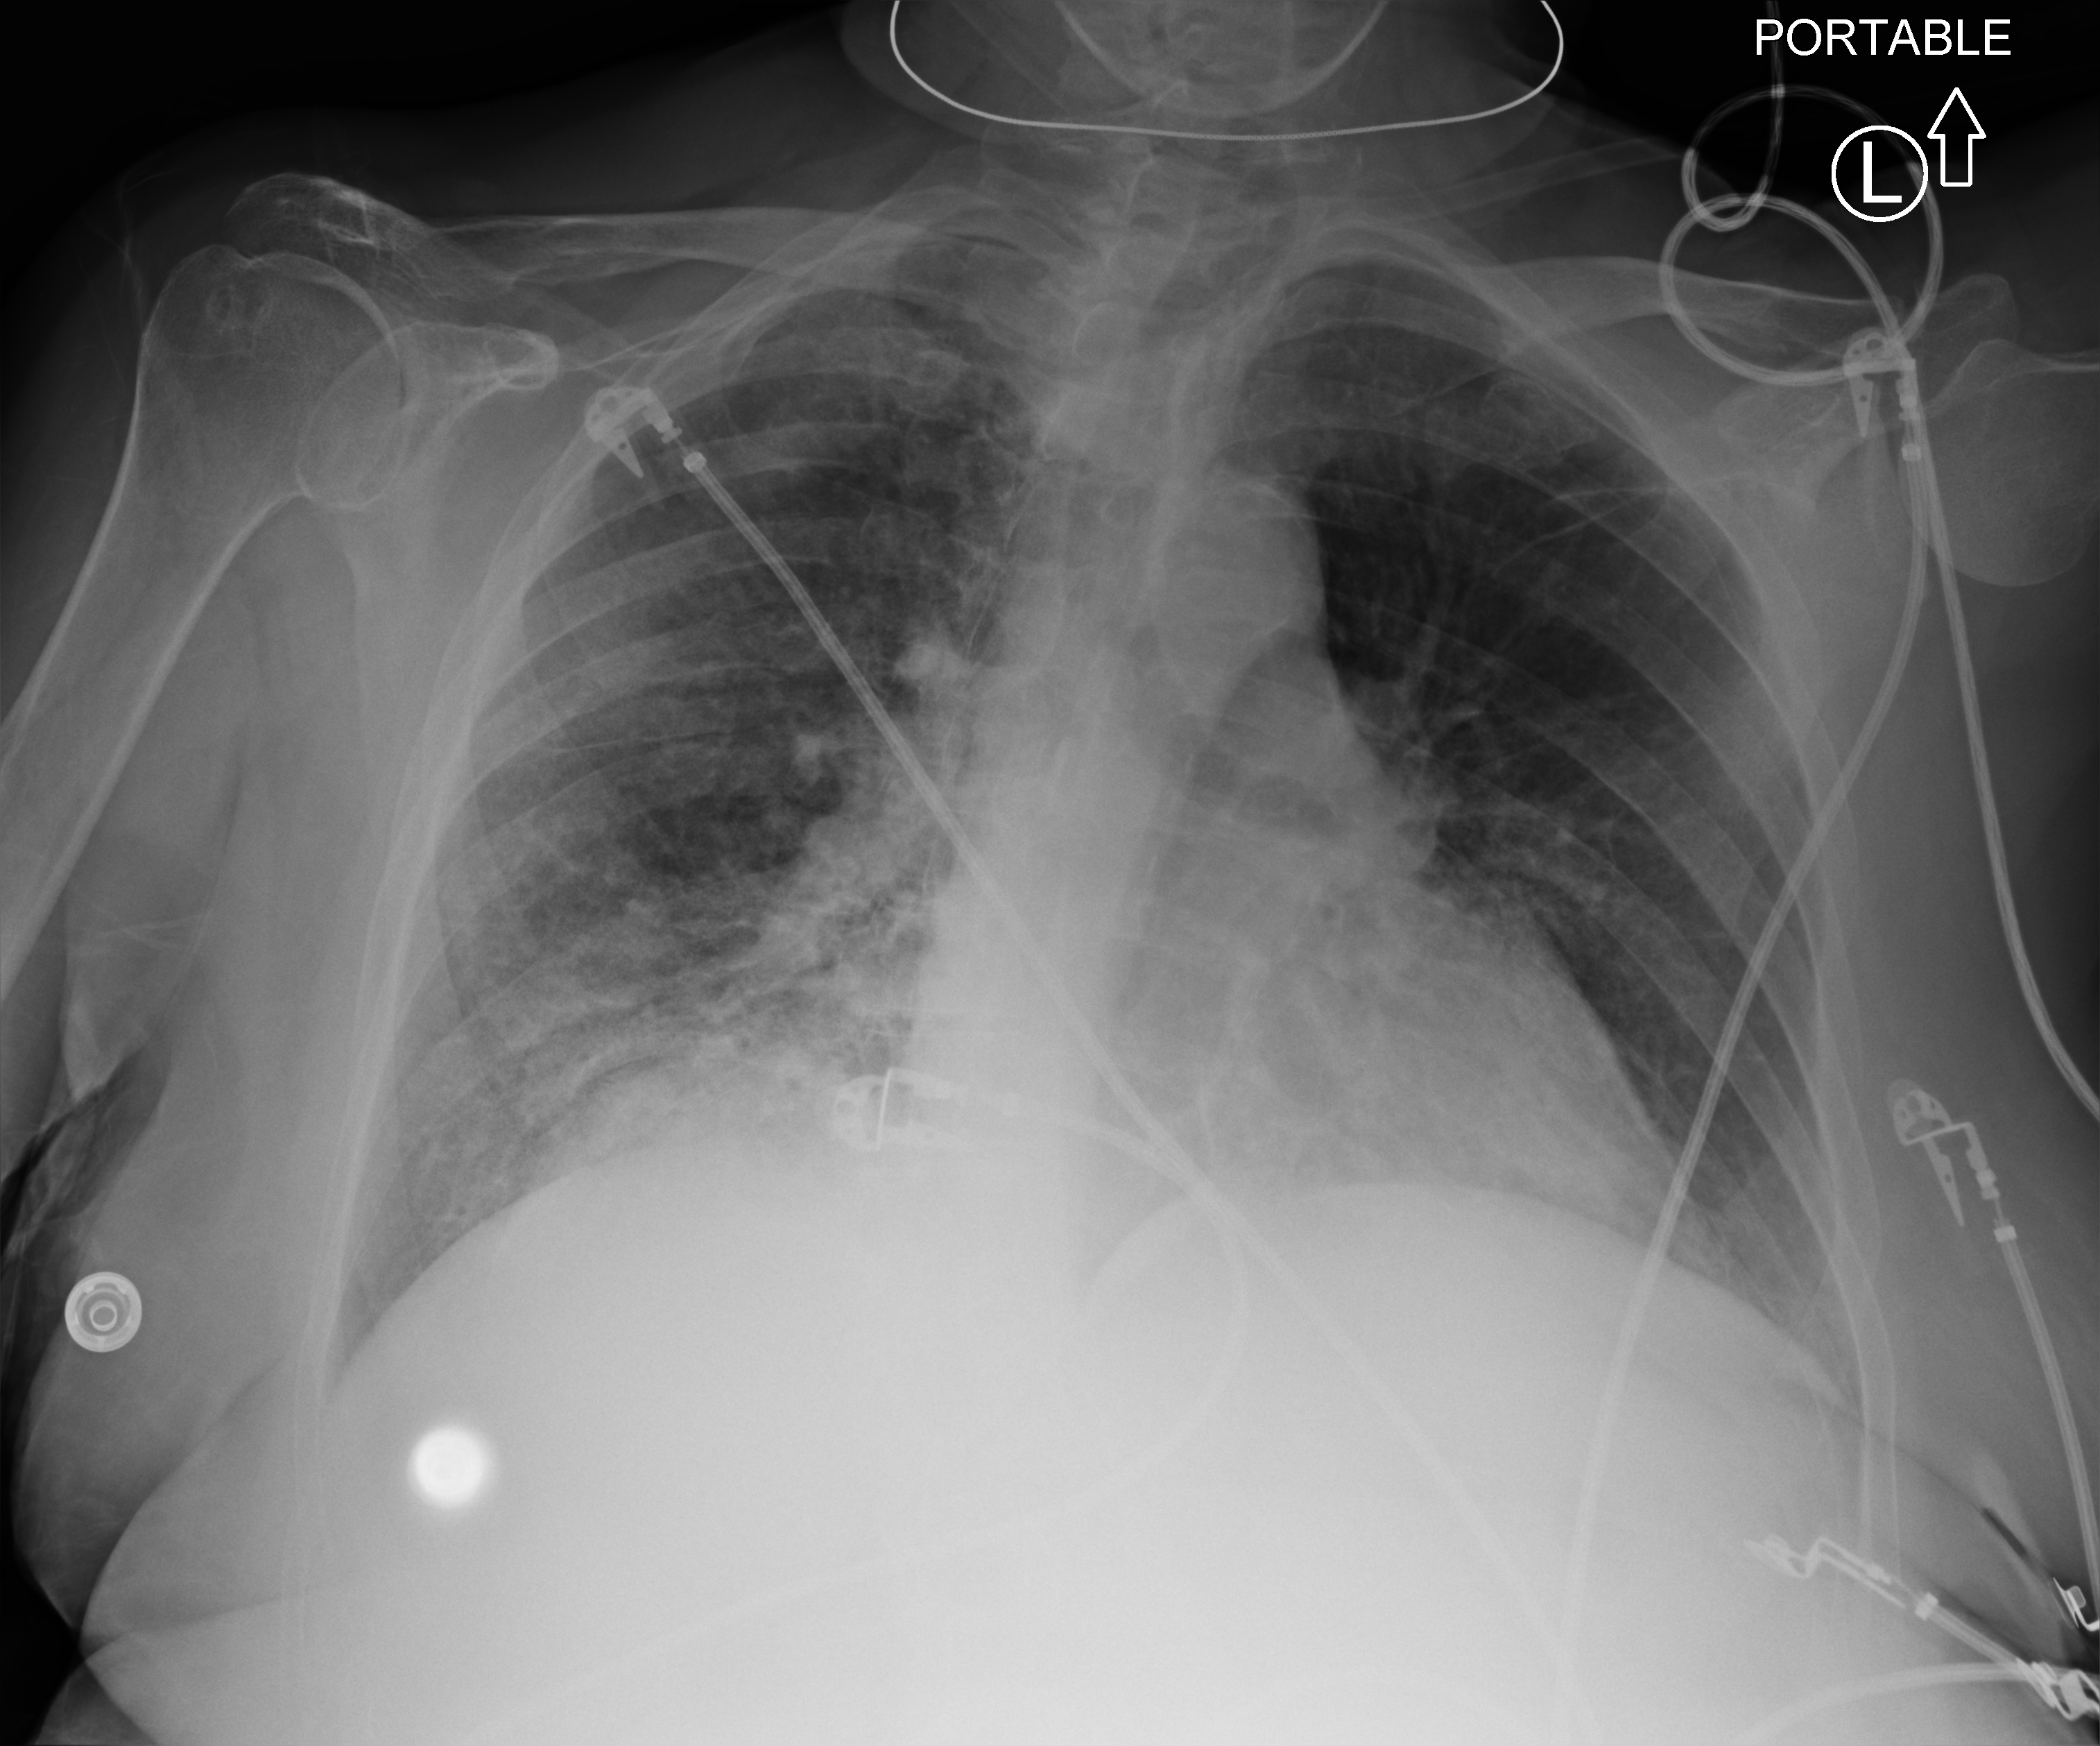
Frontal chest radiograph.
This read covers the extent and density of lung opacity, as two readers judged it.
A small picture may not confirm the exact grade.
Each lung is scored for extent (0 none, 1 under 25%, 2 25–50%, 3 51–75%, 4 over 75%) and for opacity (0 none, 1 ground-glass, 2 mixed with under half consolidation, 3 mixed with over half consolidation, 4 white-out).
Reader 1: extent right 3, left 1 (total 4); opacity right 2, left 2 (total 4).
Reader 2: extent right 3, left 2 (total 5); opacity right 2, left 2 (total 4).